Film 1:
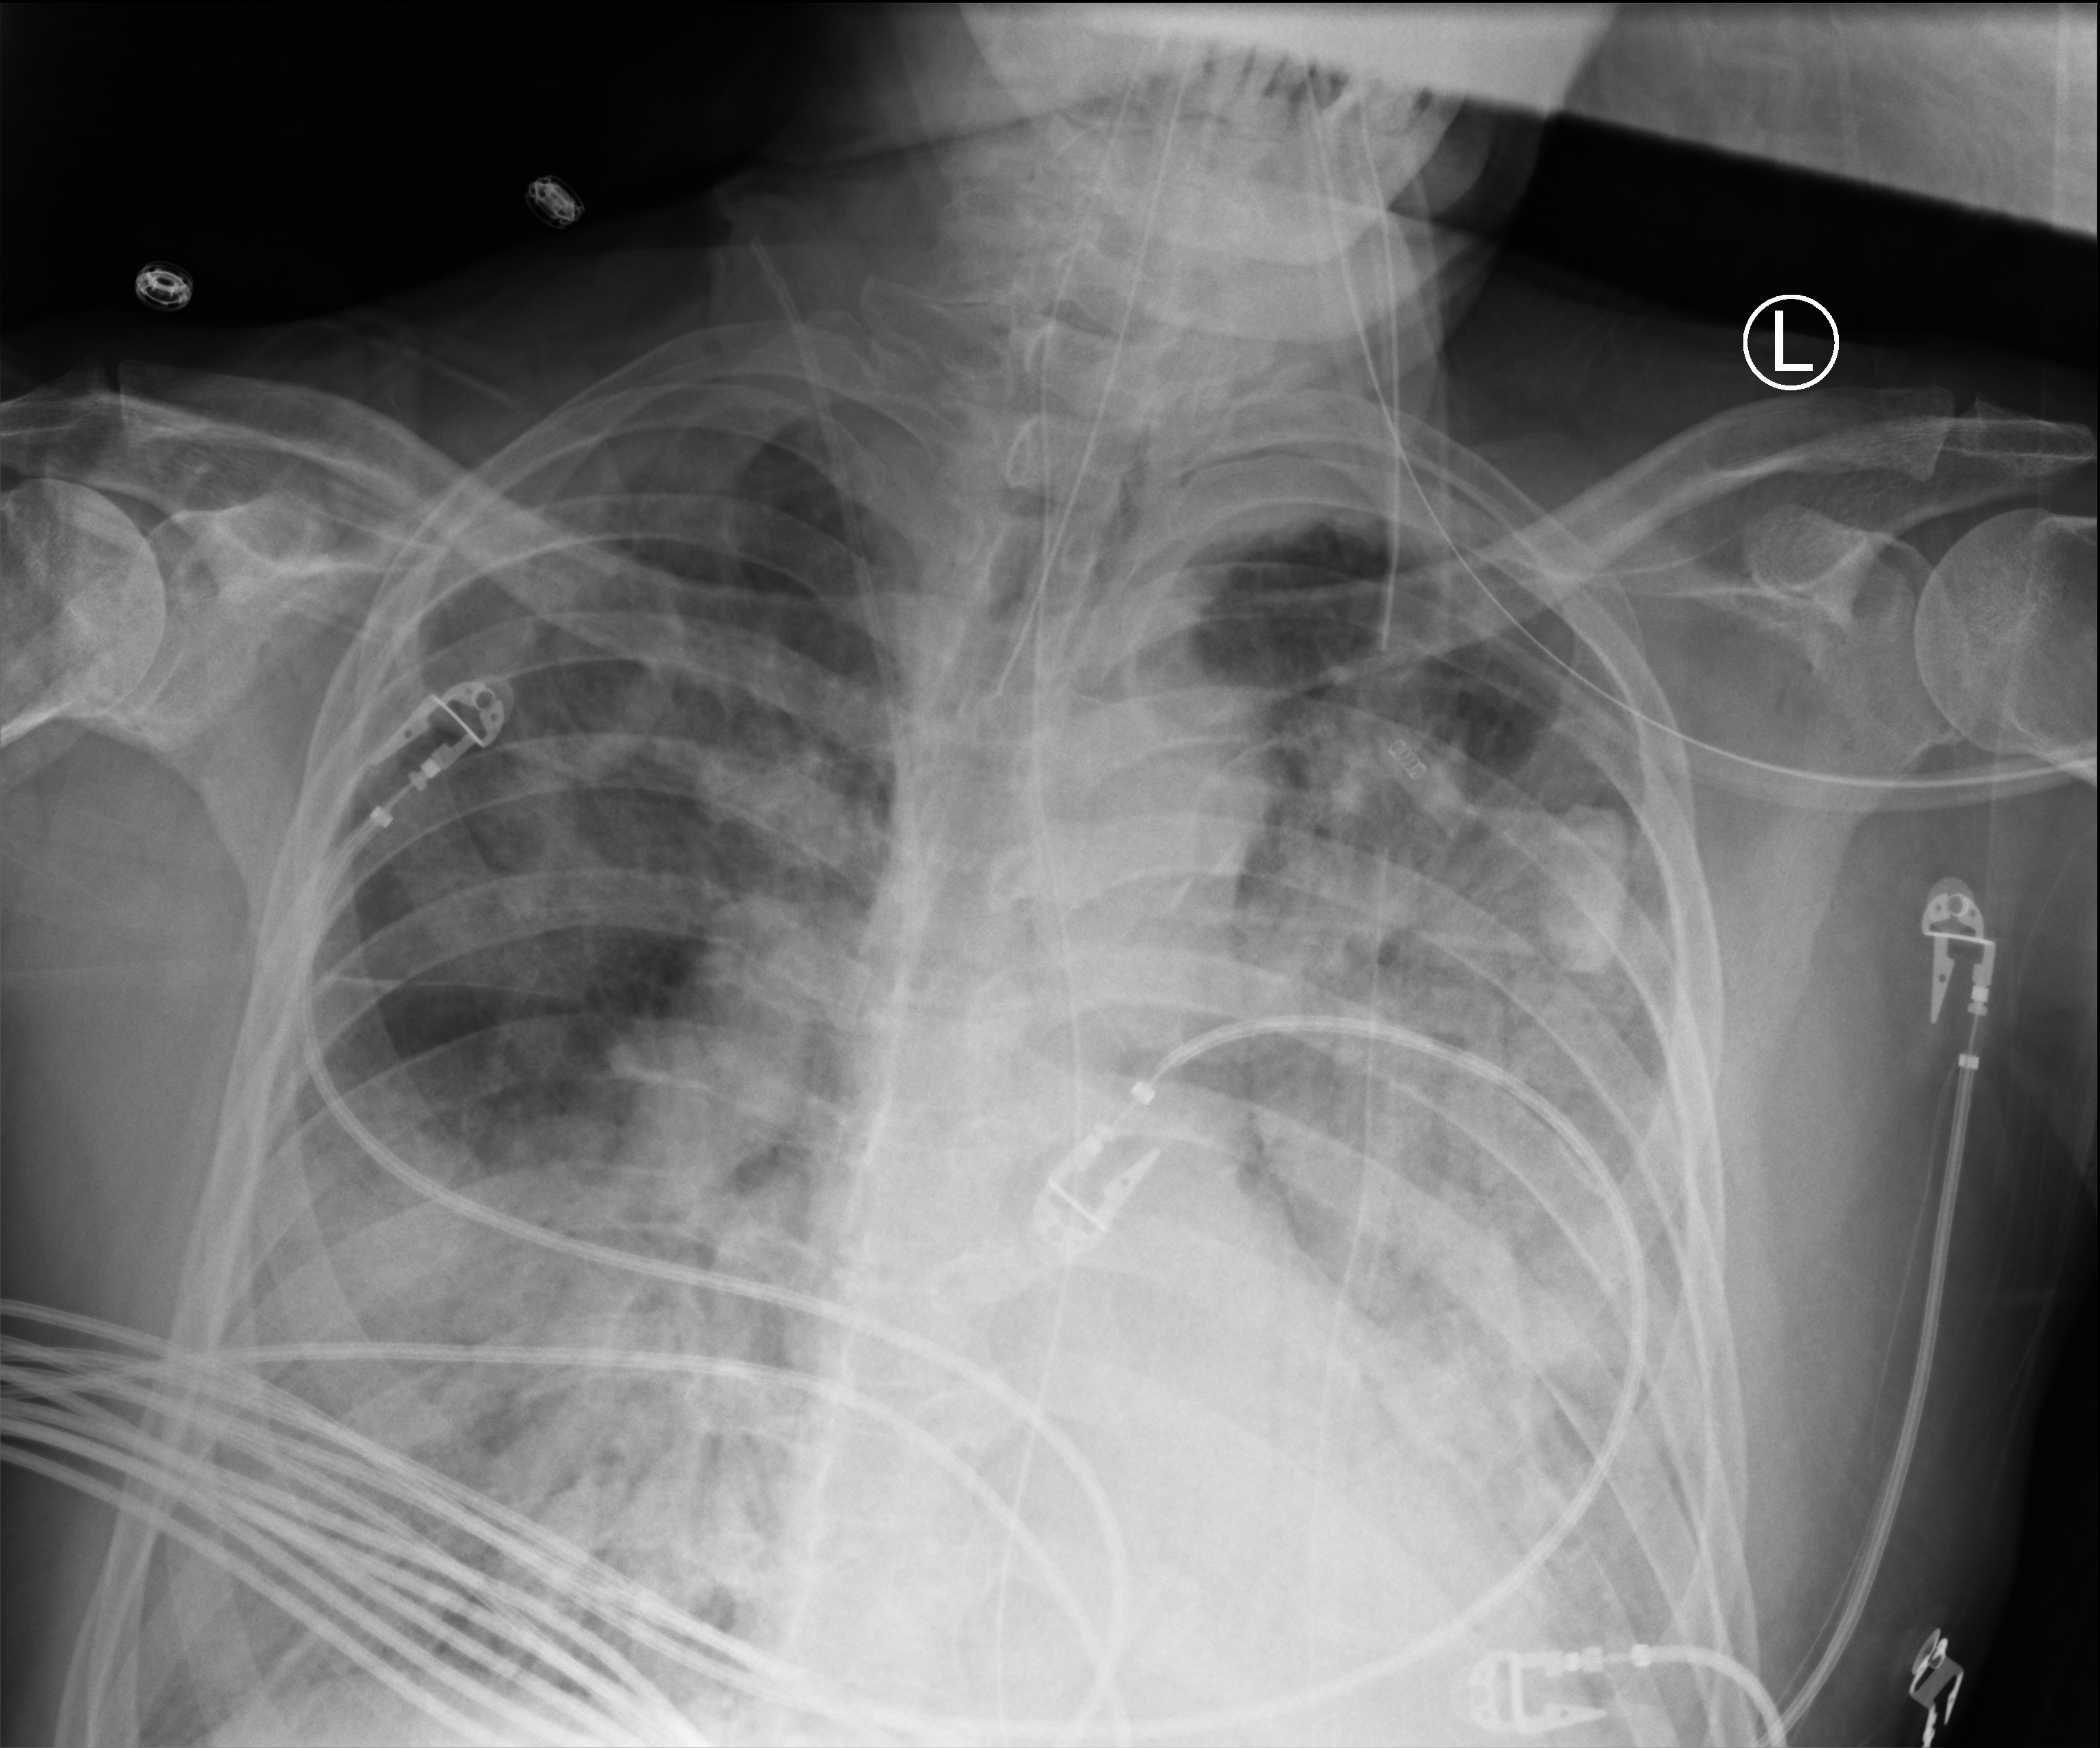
Chest X-ray, frontal view.
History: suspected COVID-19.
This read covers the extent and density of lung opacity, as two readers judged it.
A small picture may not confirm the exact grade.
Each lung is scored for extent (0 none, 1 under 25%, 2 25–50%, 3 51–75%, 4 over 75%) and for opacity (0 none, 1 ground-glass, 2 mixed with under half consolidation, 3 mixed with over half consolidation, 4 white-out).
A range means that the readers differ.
Right lung extent 3–4, opacity 3; left lung extent 4, opacity 4. Mean totals: extent 7.5 of 8, opacity 7 of 8.
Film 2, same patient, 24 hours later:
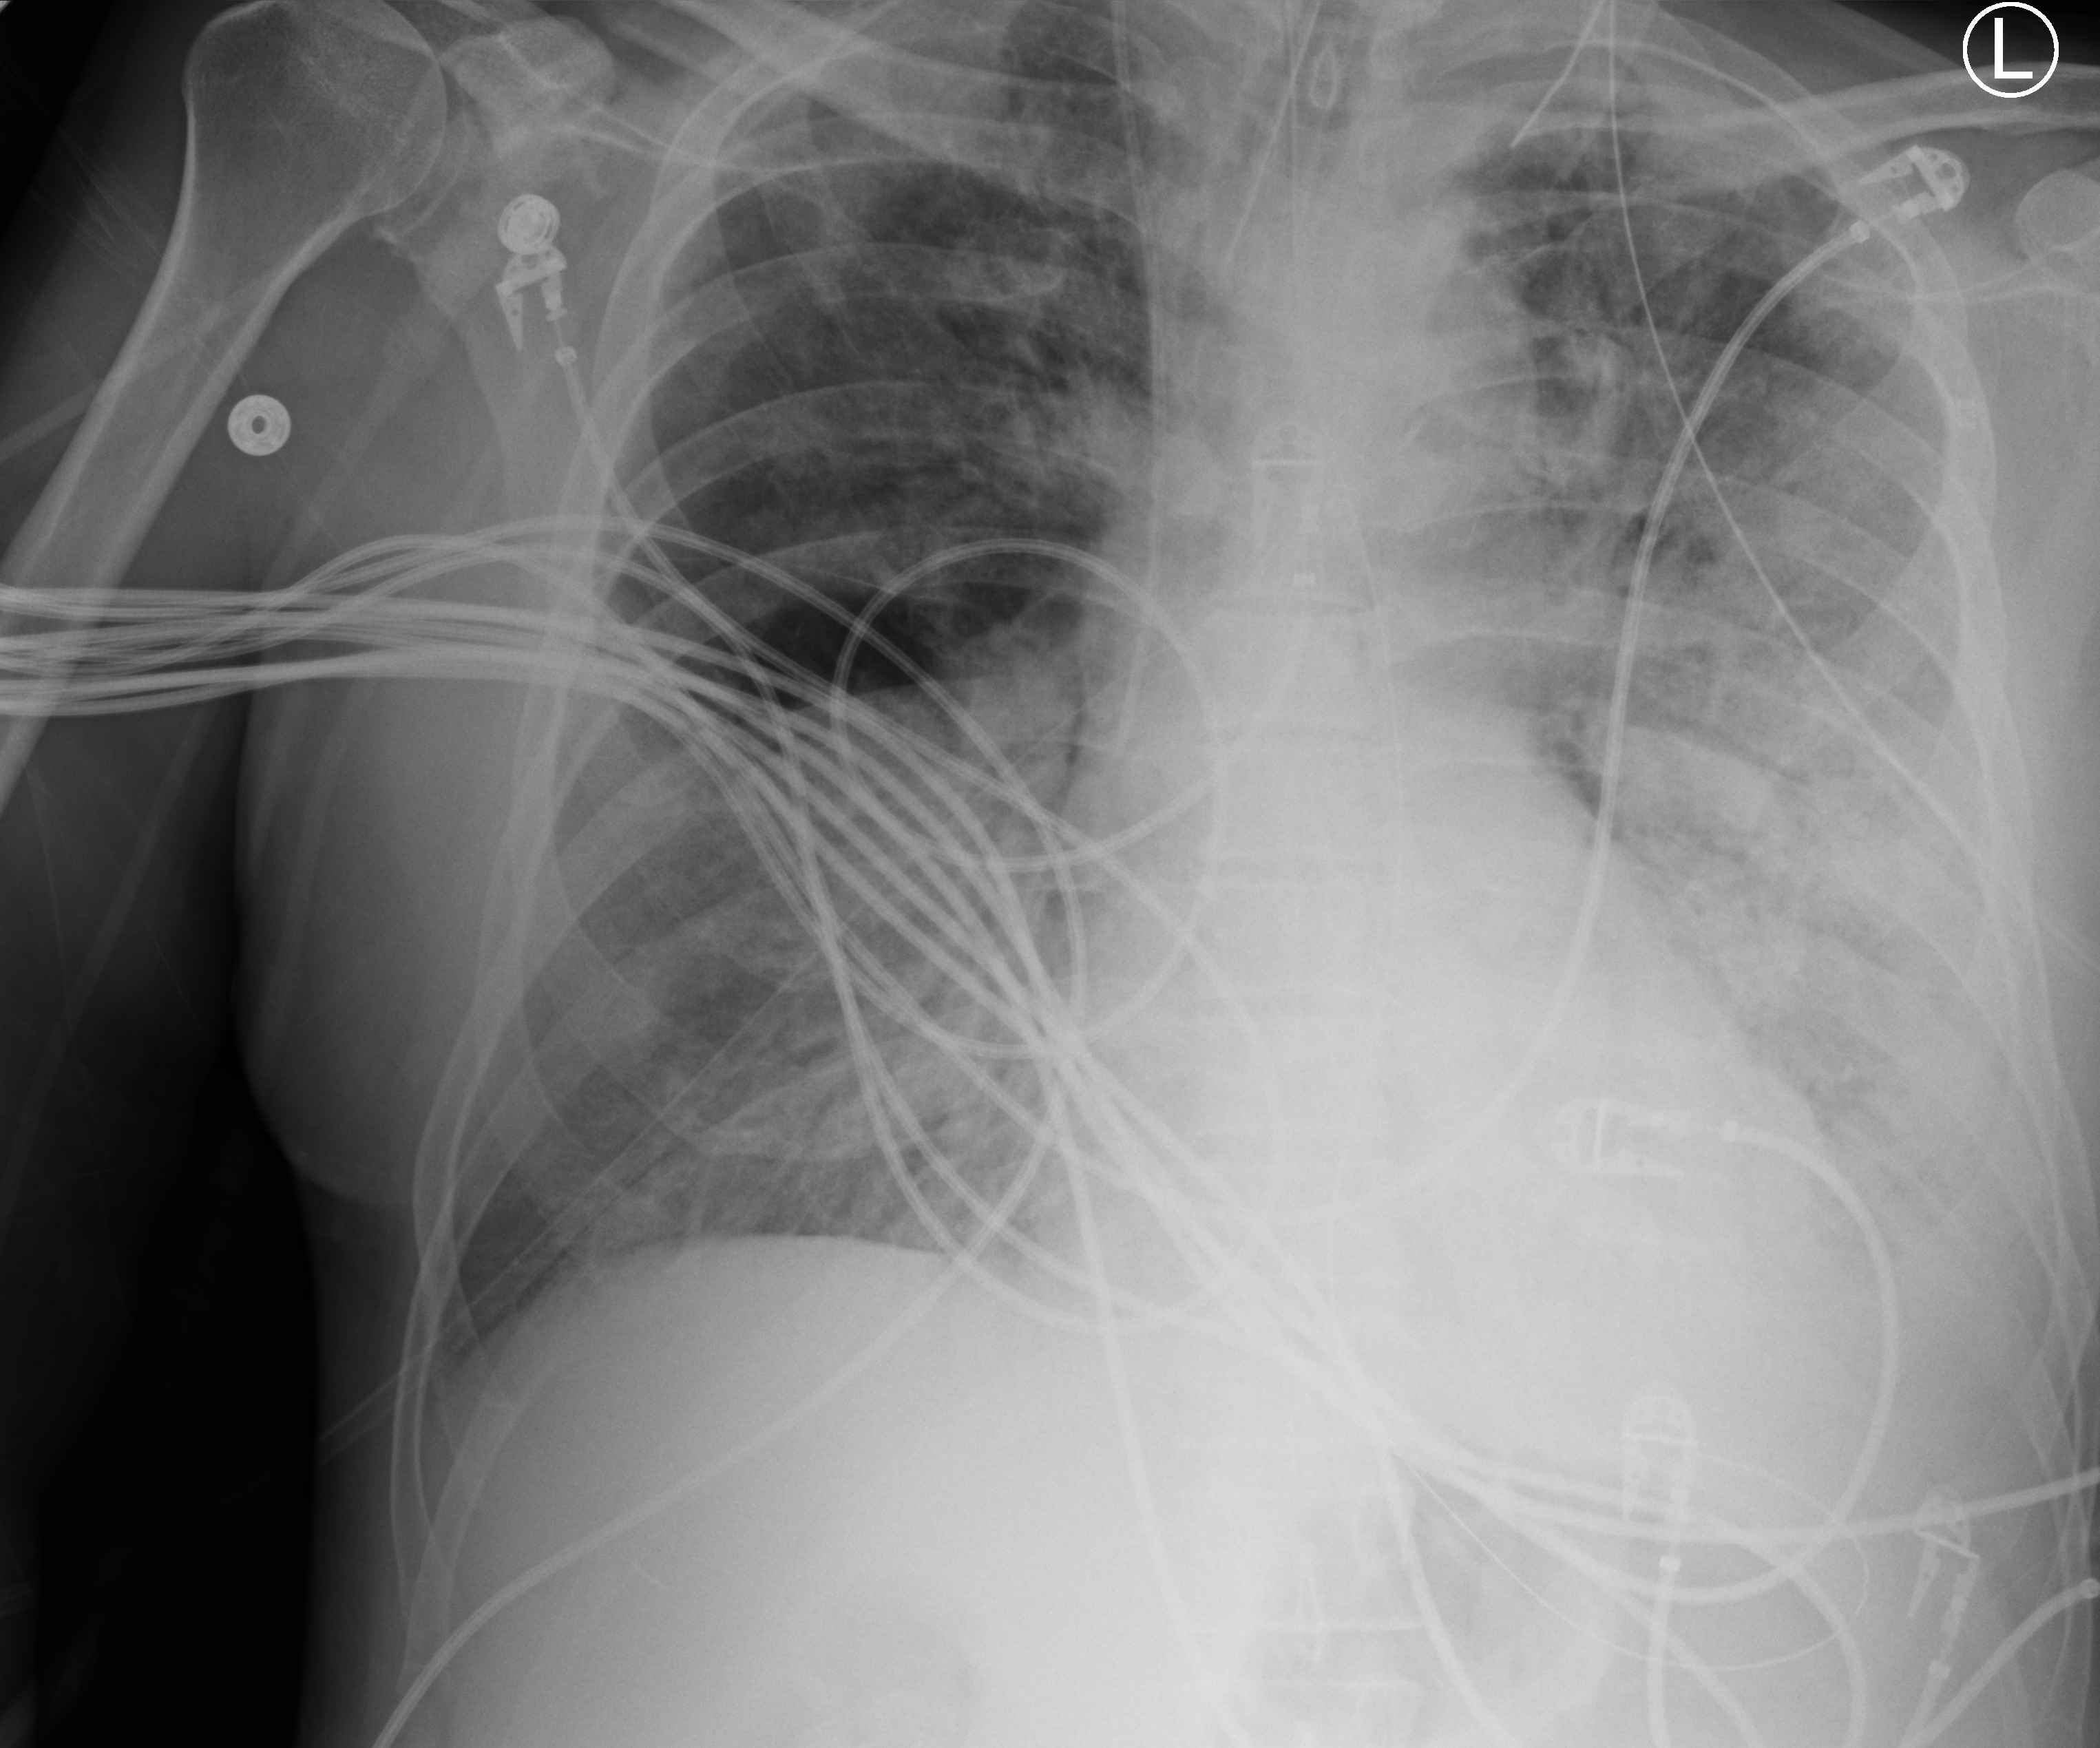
Right lung extent 3–4, opacity 2; left lung extent 4, opacity 4. Mean totals: extent 7.5 of 8, opacity 6 of 8.
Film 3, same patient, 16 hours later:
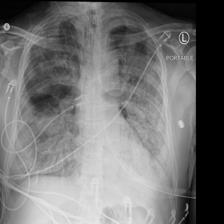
Right lung extent 3–4, opacity 3; left lung extent 4, opacity 3. Mean totals: extent 7.5 of 8, opacity 6 of 8.
Mean total extent is 7.5 of 8 on both the first and the last film.